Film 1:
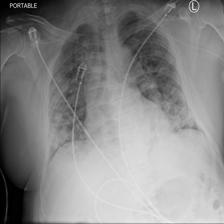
Frontal chest radiograph.
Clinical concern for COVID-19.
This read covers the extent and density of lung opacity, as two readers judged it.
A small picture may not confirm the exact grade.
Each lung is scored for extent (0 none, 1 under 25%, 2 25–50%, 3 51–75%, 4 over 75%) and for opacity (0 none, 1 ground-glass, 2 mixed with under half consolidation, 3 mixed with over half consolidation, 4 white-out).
Reader 1: extent right 3, left 2 (total 5); opacity right 2, left 2 (total 4).
Reader 2: extent right 3, left 3 (total 6); opacity right 3, left 3 (total 6).
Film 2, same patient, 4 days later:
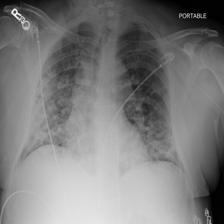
Reader 1: extent right 3, left 2 (total 5); opacity right 3, left 2 (total 5).
Reader 2: extent right 3, left 2 (total 5); opacity right 3, left 2 (total 5).
From the first film to the last, mean total extent fell from 5.5 to 5 of 8.